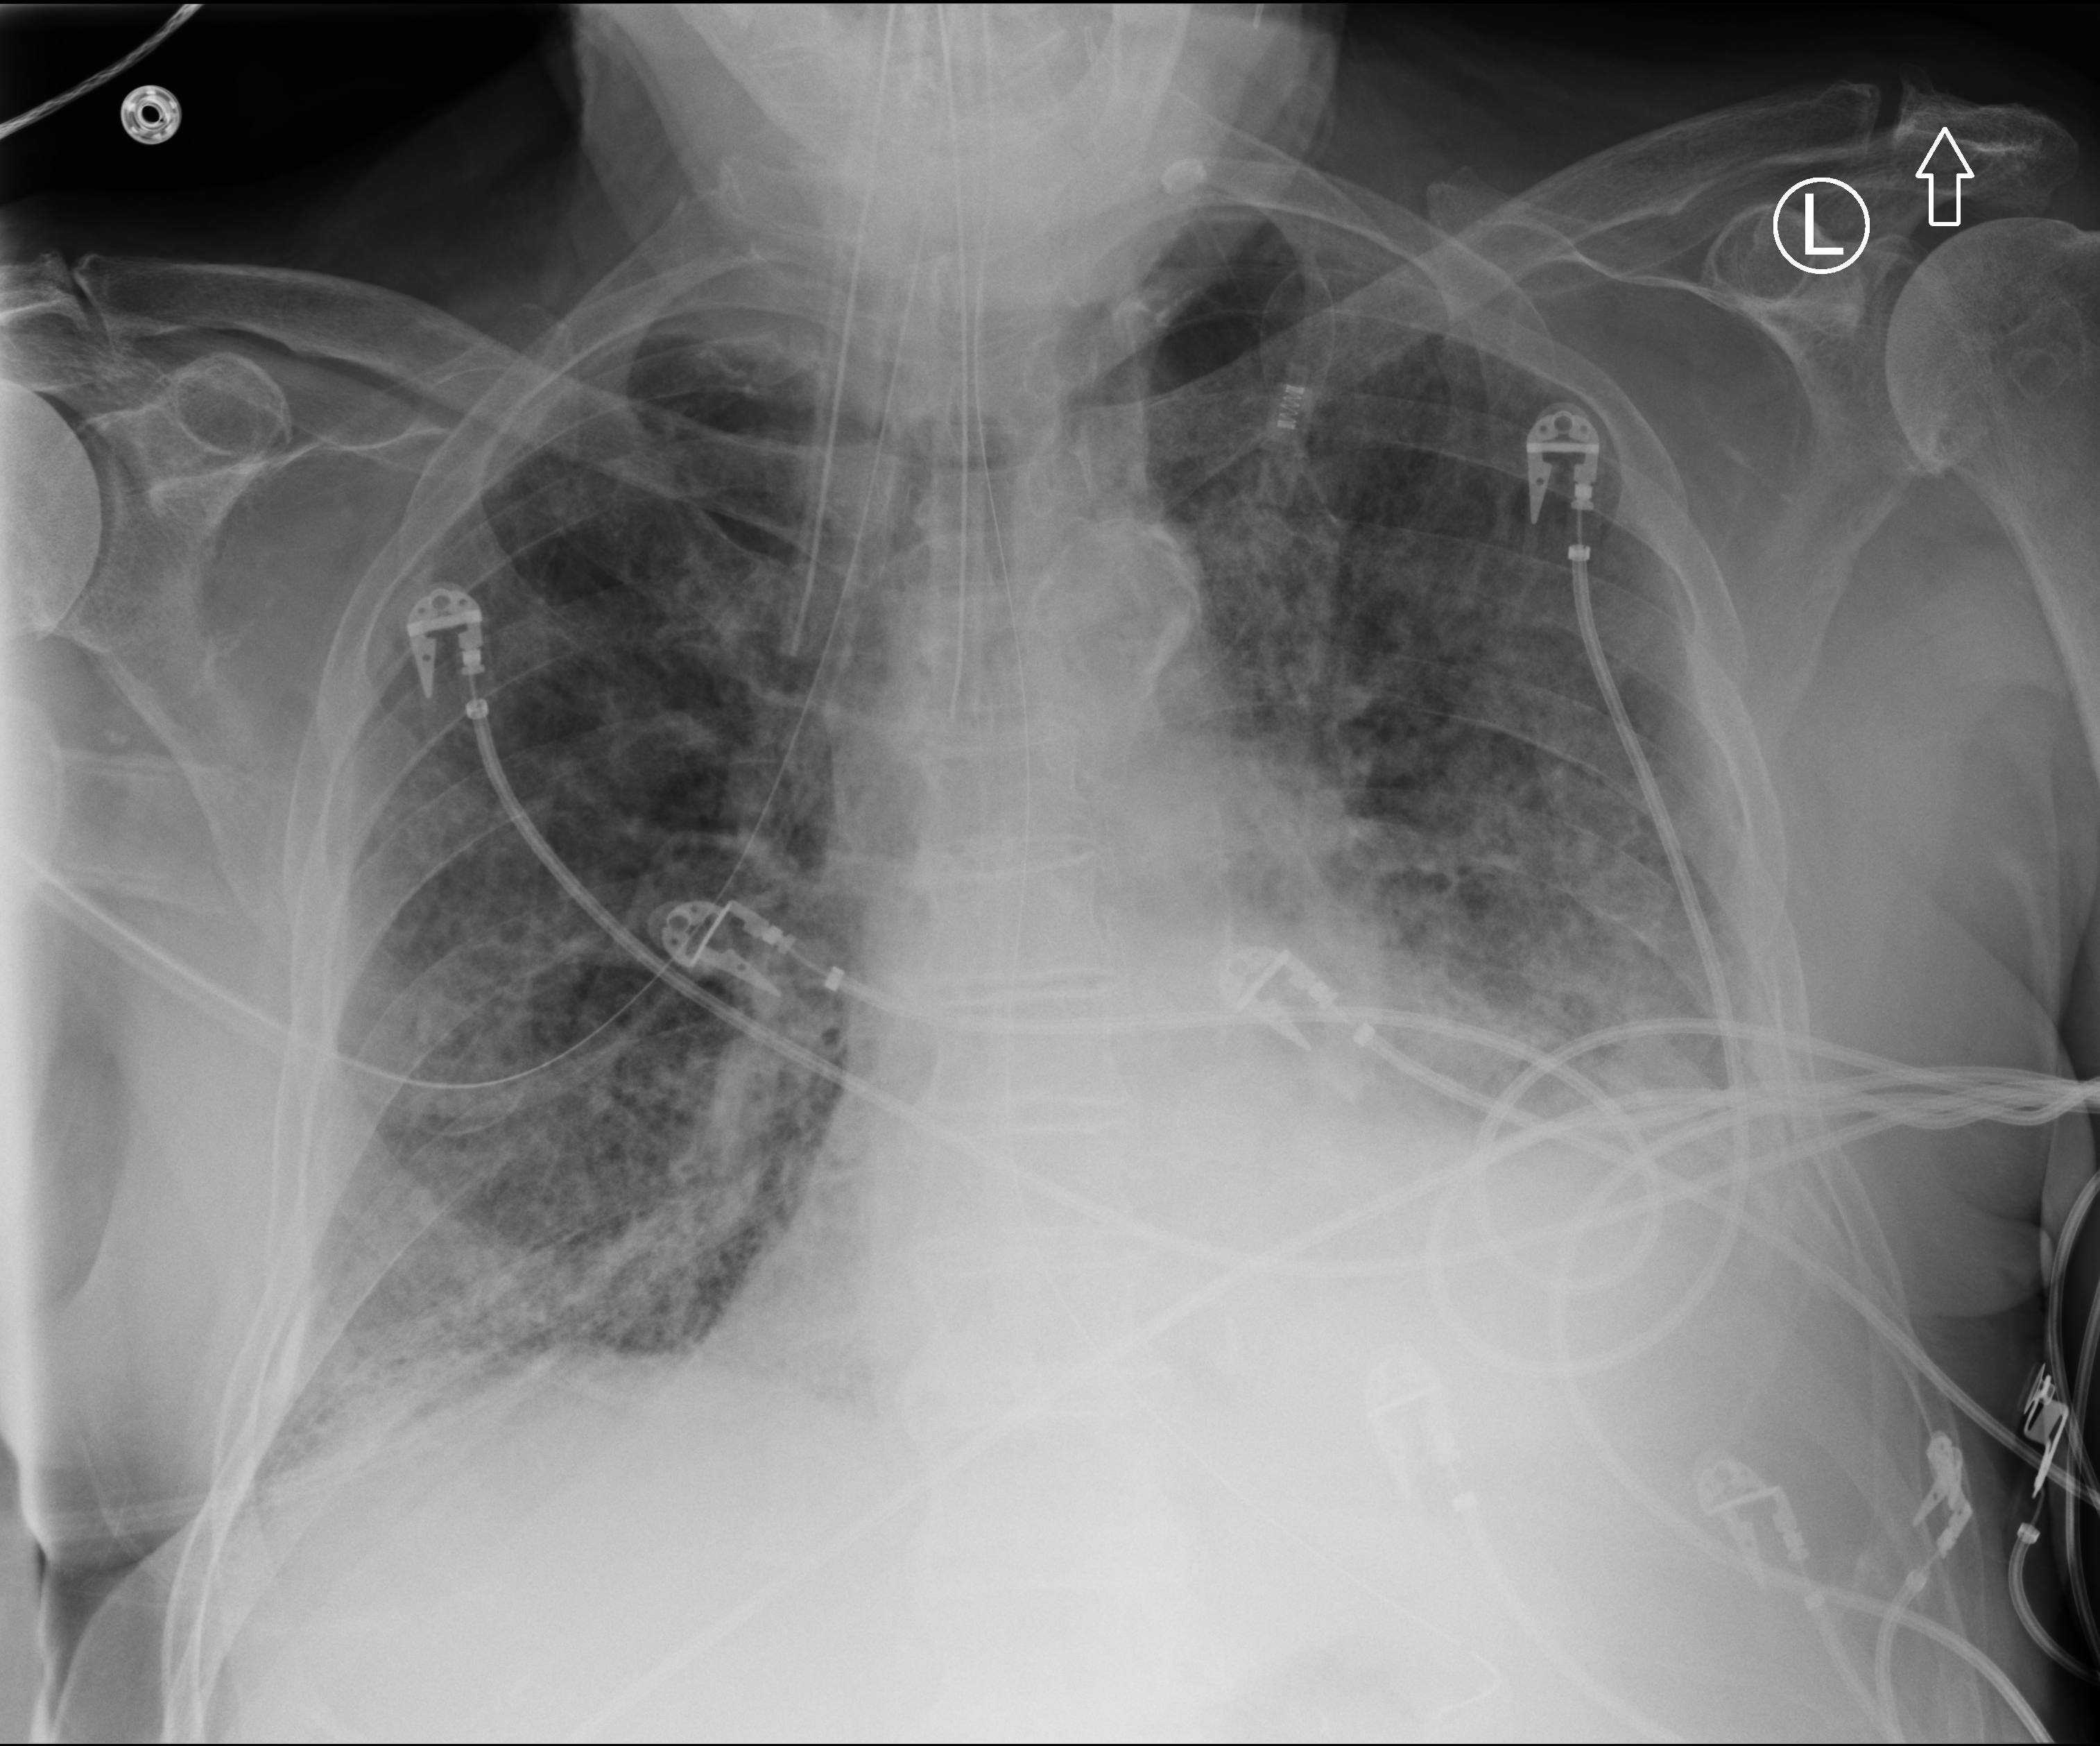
Frontal chest film.
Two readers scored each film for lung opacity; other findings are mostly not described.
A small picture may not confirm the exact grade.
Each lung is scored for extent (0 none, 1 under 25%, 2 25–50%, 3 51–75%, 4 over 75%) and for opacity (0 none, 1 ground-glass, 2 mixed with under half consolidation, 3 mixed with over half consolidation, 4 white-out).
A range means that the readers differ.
Right lung extent 3, opacity 2; left lung extent 3–4, opacity 2. Mean totals: extent 6.5 of 8, opacity 4 of 8.